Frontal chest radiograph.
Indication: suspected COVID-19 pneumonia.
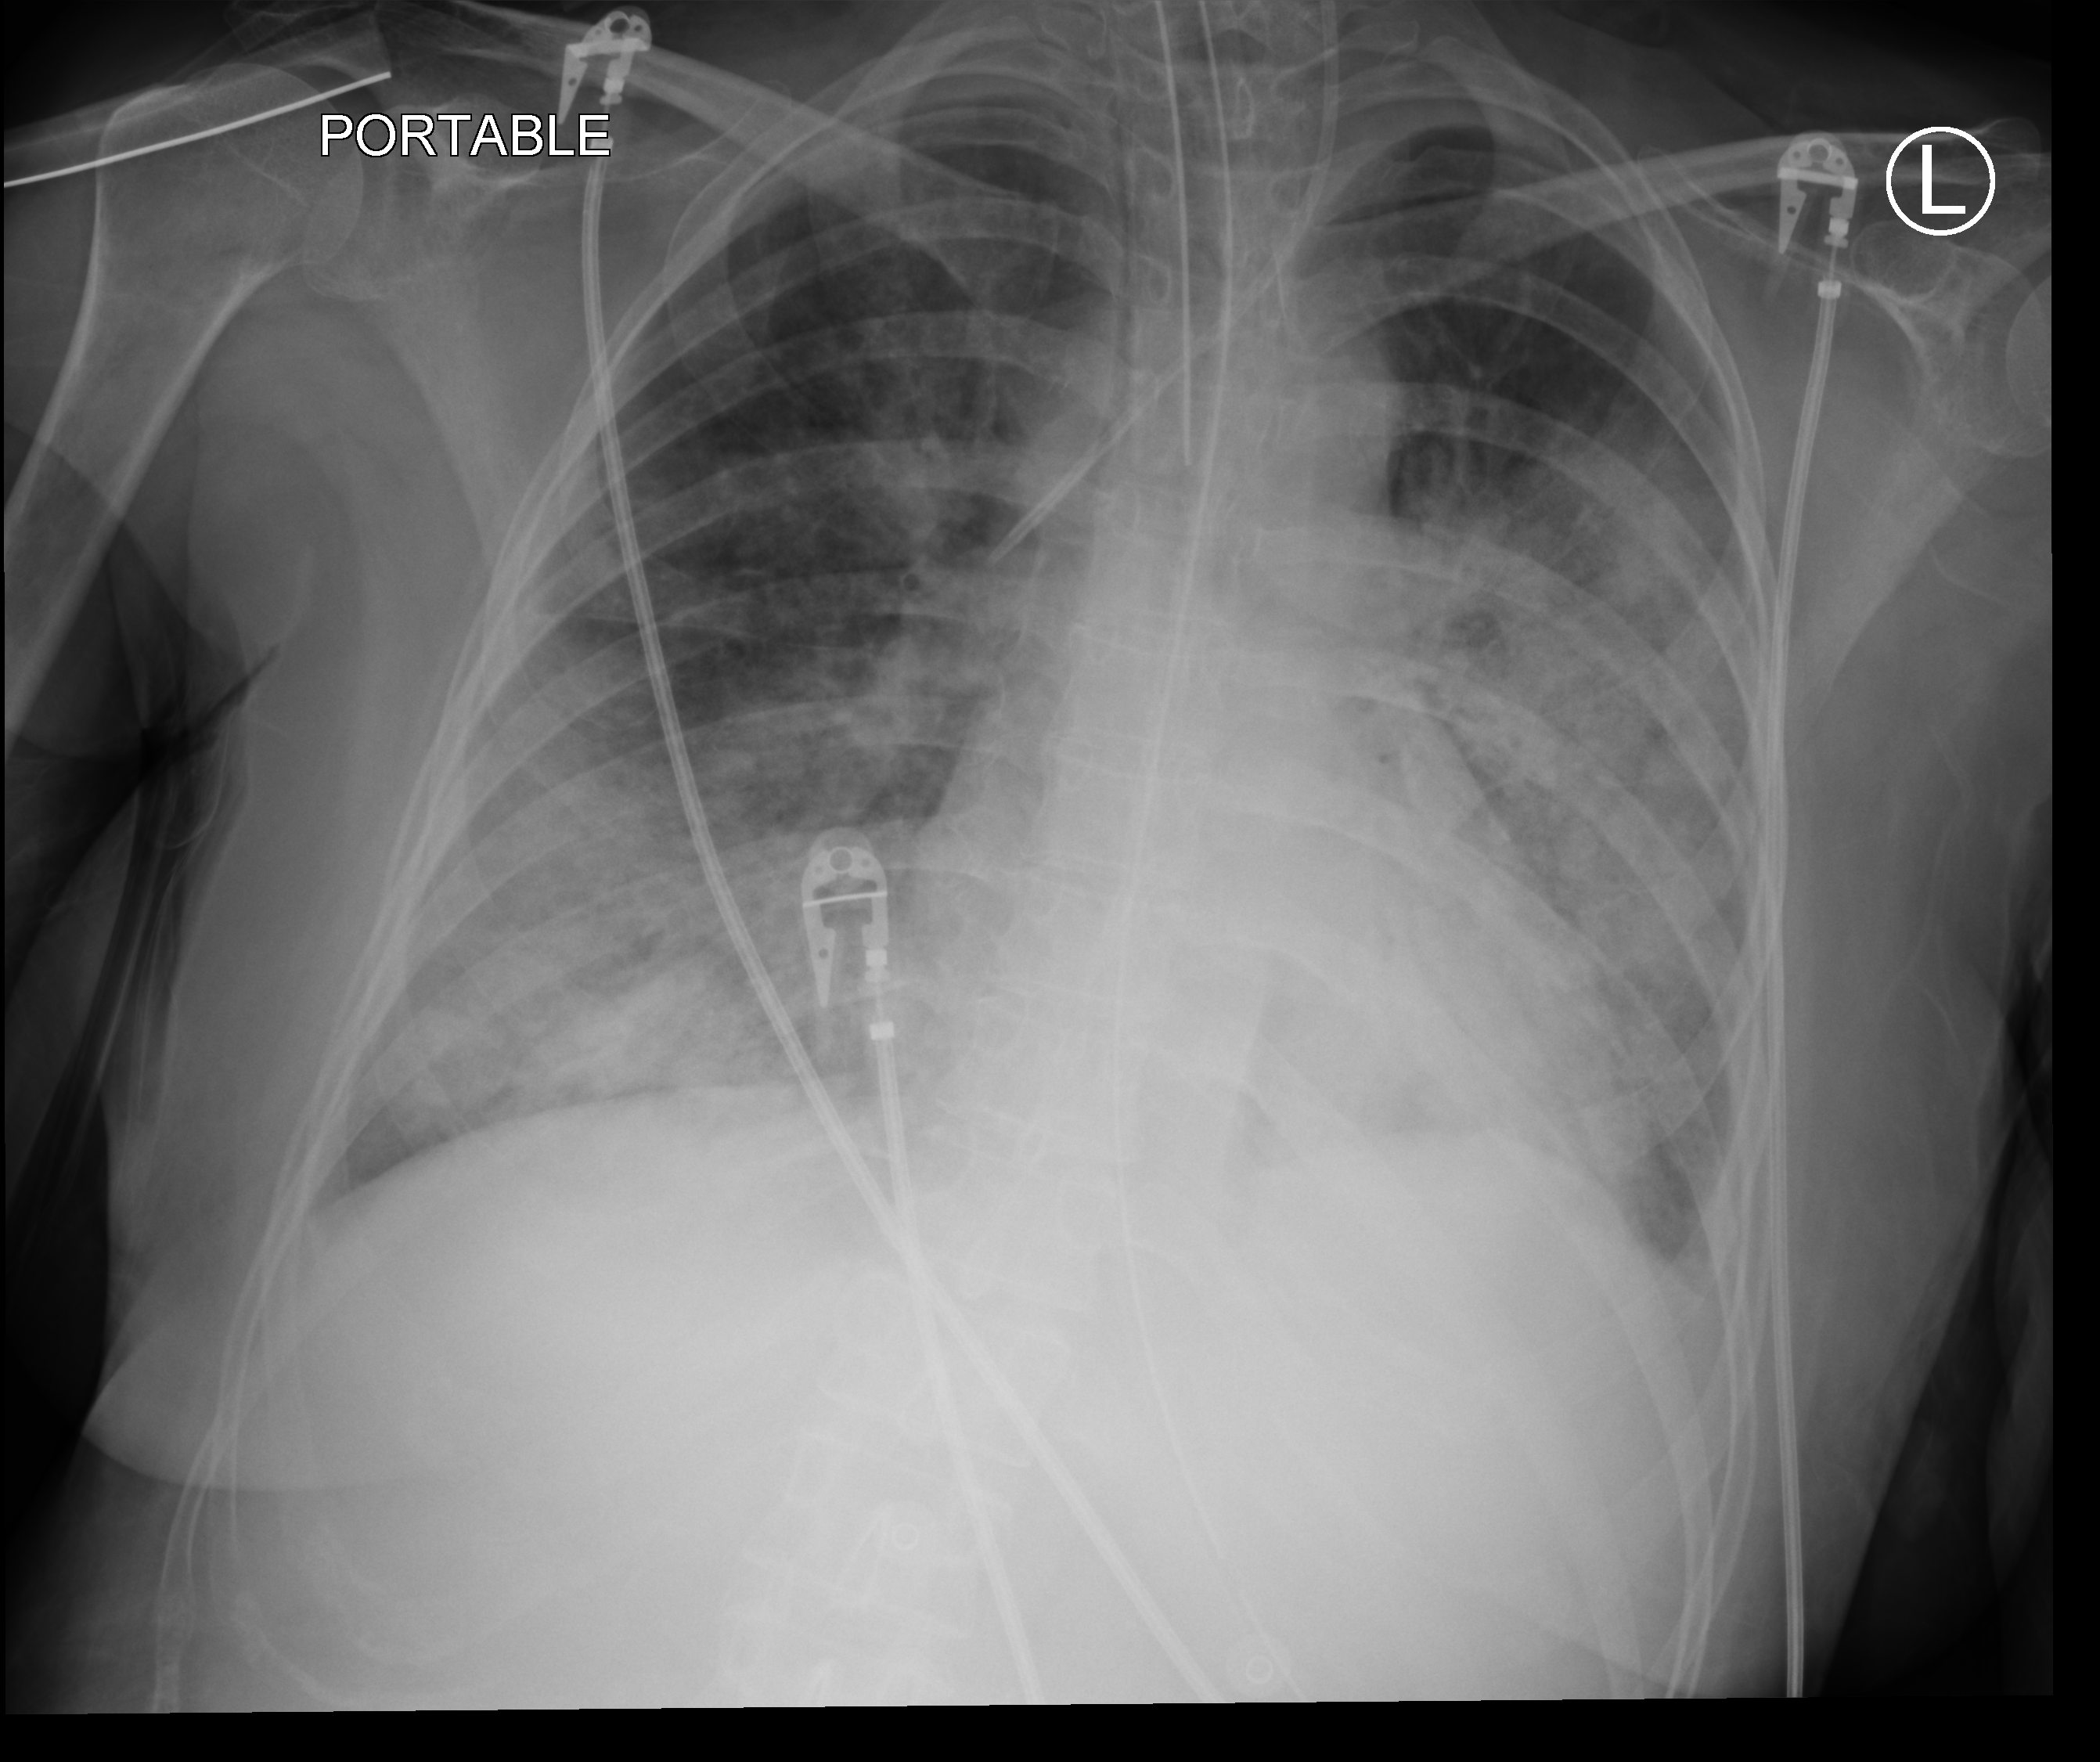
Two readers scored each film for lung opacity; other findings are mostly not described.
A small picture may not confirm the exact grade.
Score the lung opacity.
Right lung: mixed opacity, mostly consolidation, involving 51–75%. Left lung: the densest grade of opacity (grade 4, white-out), involving 51–75%.